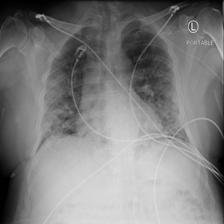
Frontal chest radiograph.
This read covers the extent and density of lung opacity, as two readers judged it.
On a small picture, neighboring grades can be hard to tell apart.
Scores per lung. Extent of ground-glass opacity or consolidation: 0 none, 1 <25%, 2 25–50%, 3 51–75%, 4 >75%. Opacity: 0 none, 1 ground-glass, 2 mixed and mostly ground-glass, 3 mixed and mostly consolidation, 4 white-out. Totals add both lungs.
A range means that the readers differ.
Right lung extent 3, opacity 2; left lung extent 2–3, opacity 2. Mean totals: extent 5.5 of 8, opacity 4 of 8.